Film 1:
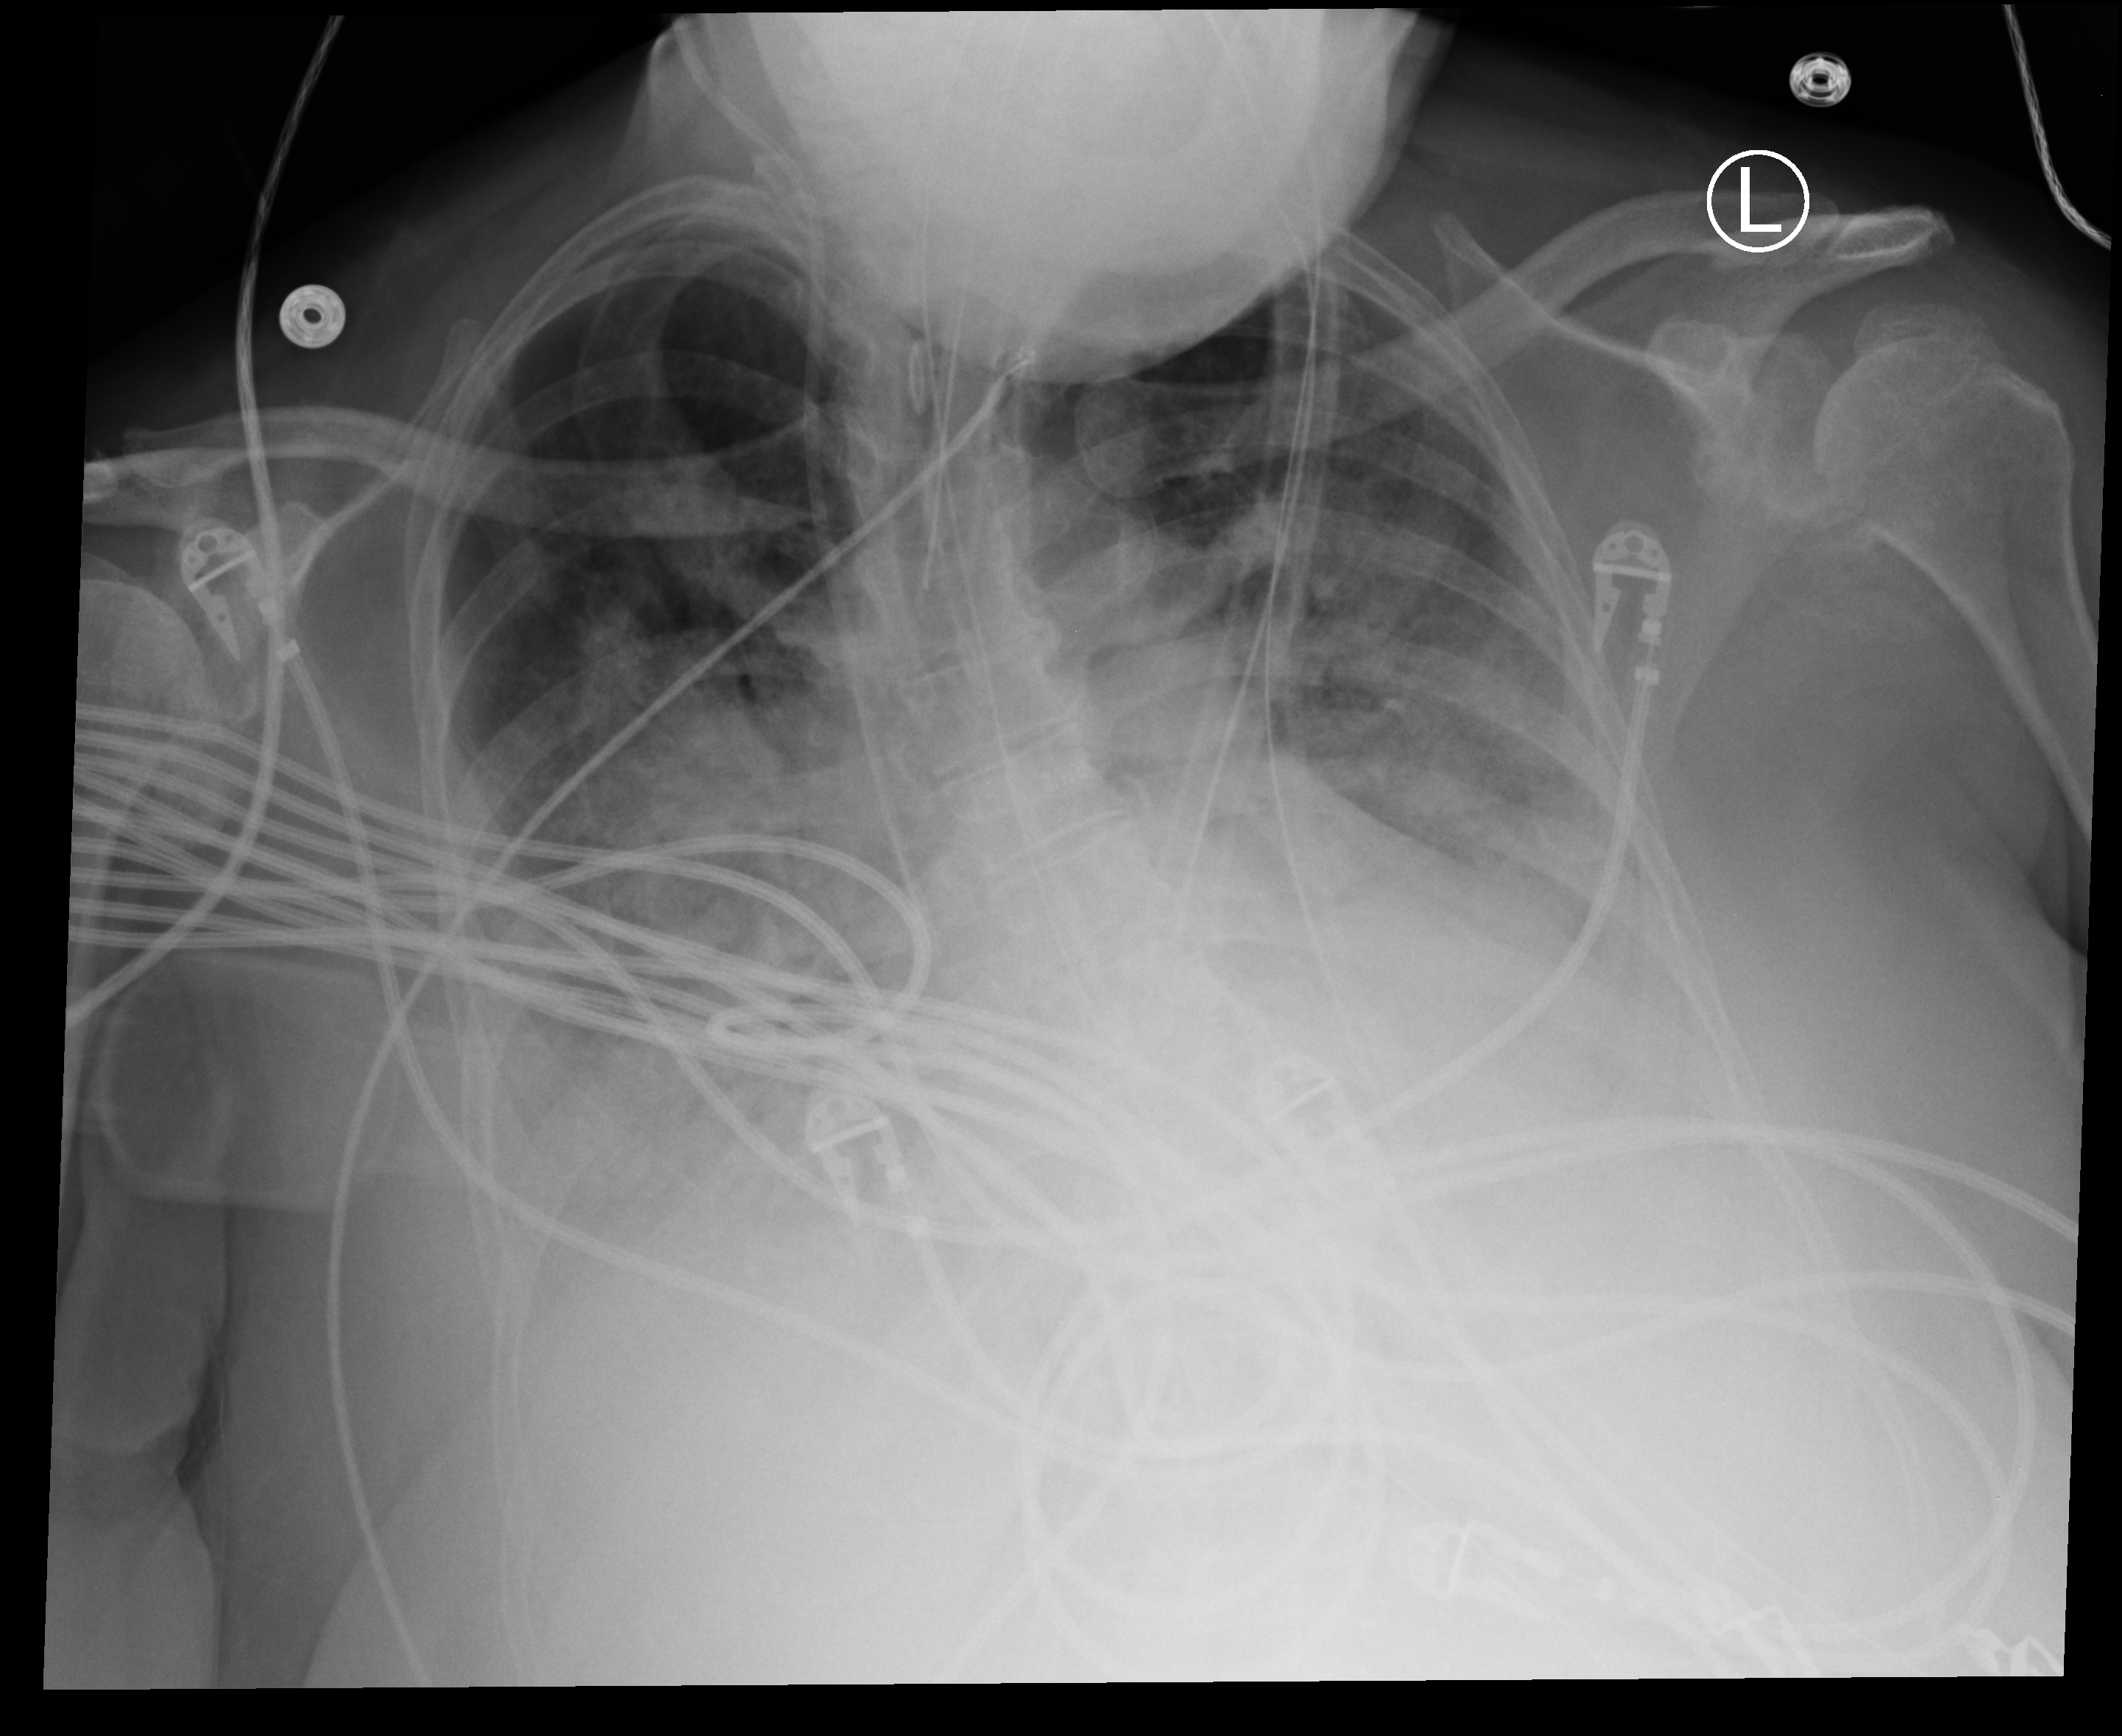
Chest X-ray, frontal view.
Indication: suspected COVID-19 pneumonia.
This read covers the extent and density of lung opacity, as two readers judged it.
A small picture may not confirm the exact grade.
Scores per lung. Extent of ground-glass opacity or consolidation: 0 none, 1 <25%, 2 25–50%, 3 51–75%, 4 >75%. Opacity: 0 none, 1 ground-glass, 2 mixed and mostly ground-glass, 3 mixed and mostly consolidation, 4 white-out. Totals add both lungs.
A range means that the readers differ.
Right lung extent 3–4, opacity 3; left lung extent 4, opacity 2. Mean totals: extent 7.5 of 8, opacity 5 of 8.
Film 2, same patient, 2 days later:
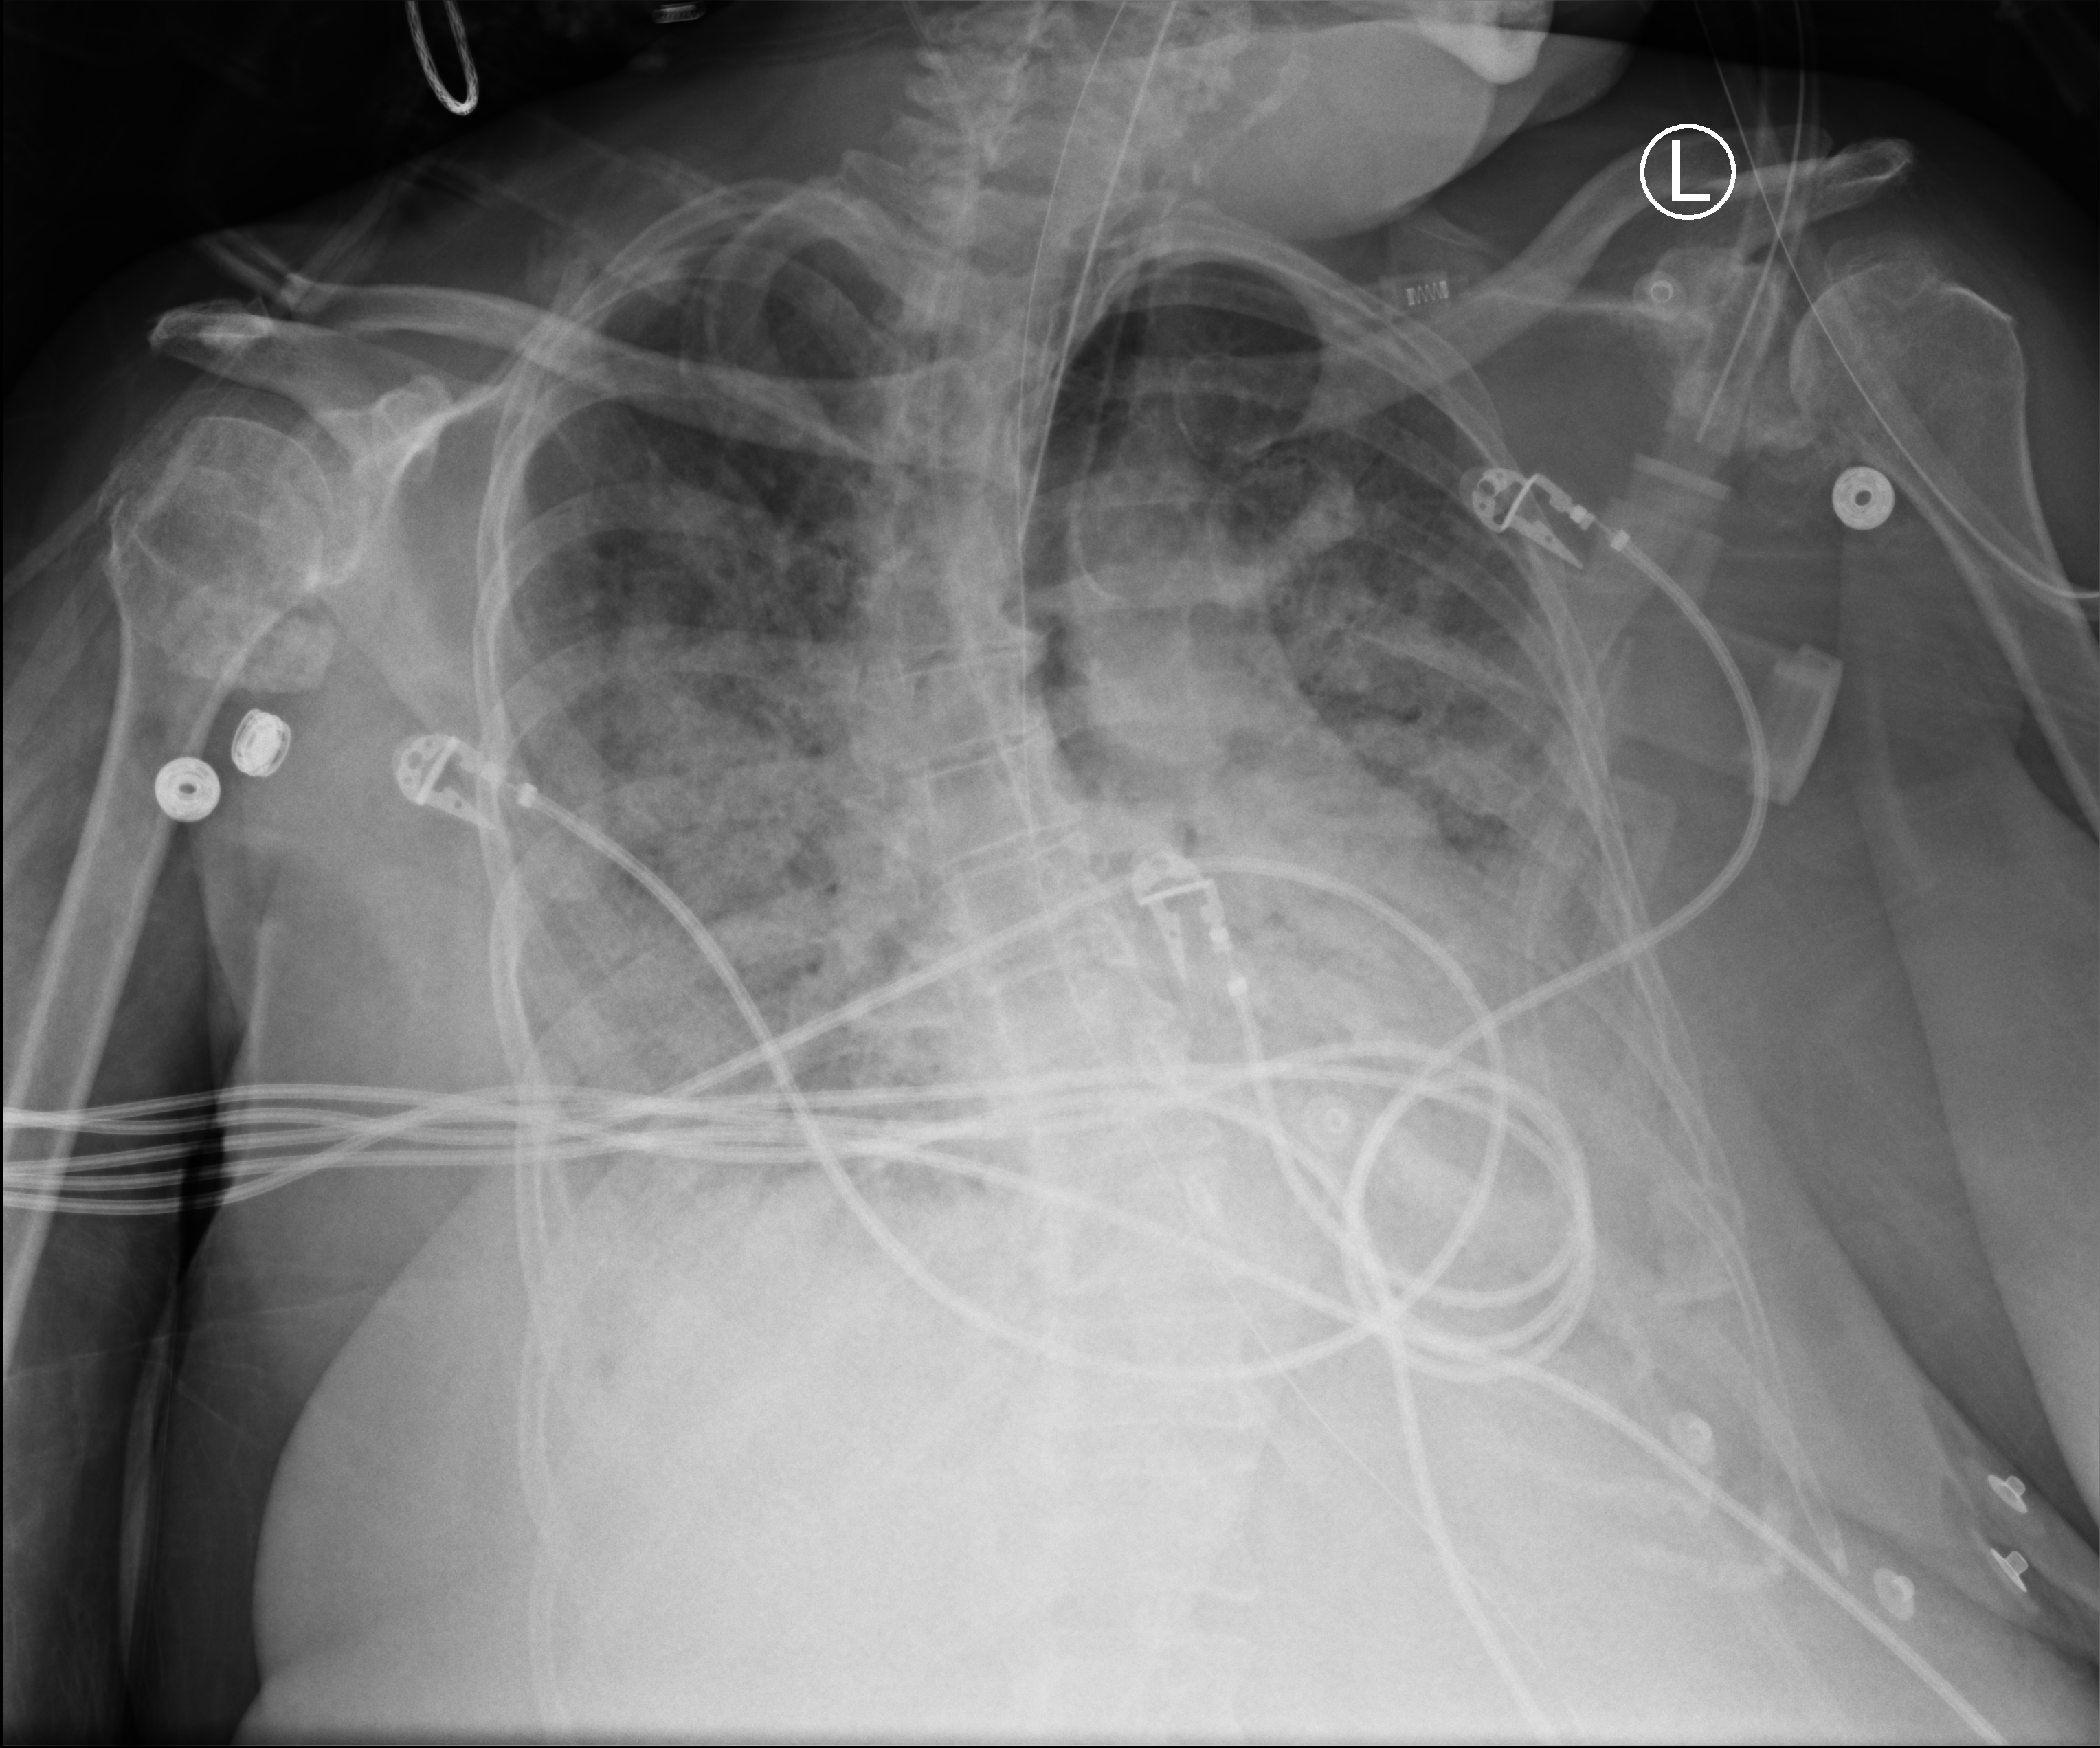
Right lung extent 3–4, opacity 3; left lung extent 4, opacity 3. Mean totals: extent 7.5 of 8, opacity 6 of 8.
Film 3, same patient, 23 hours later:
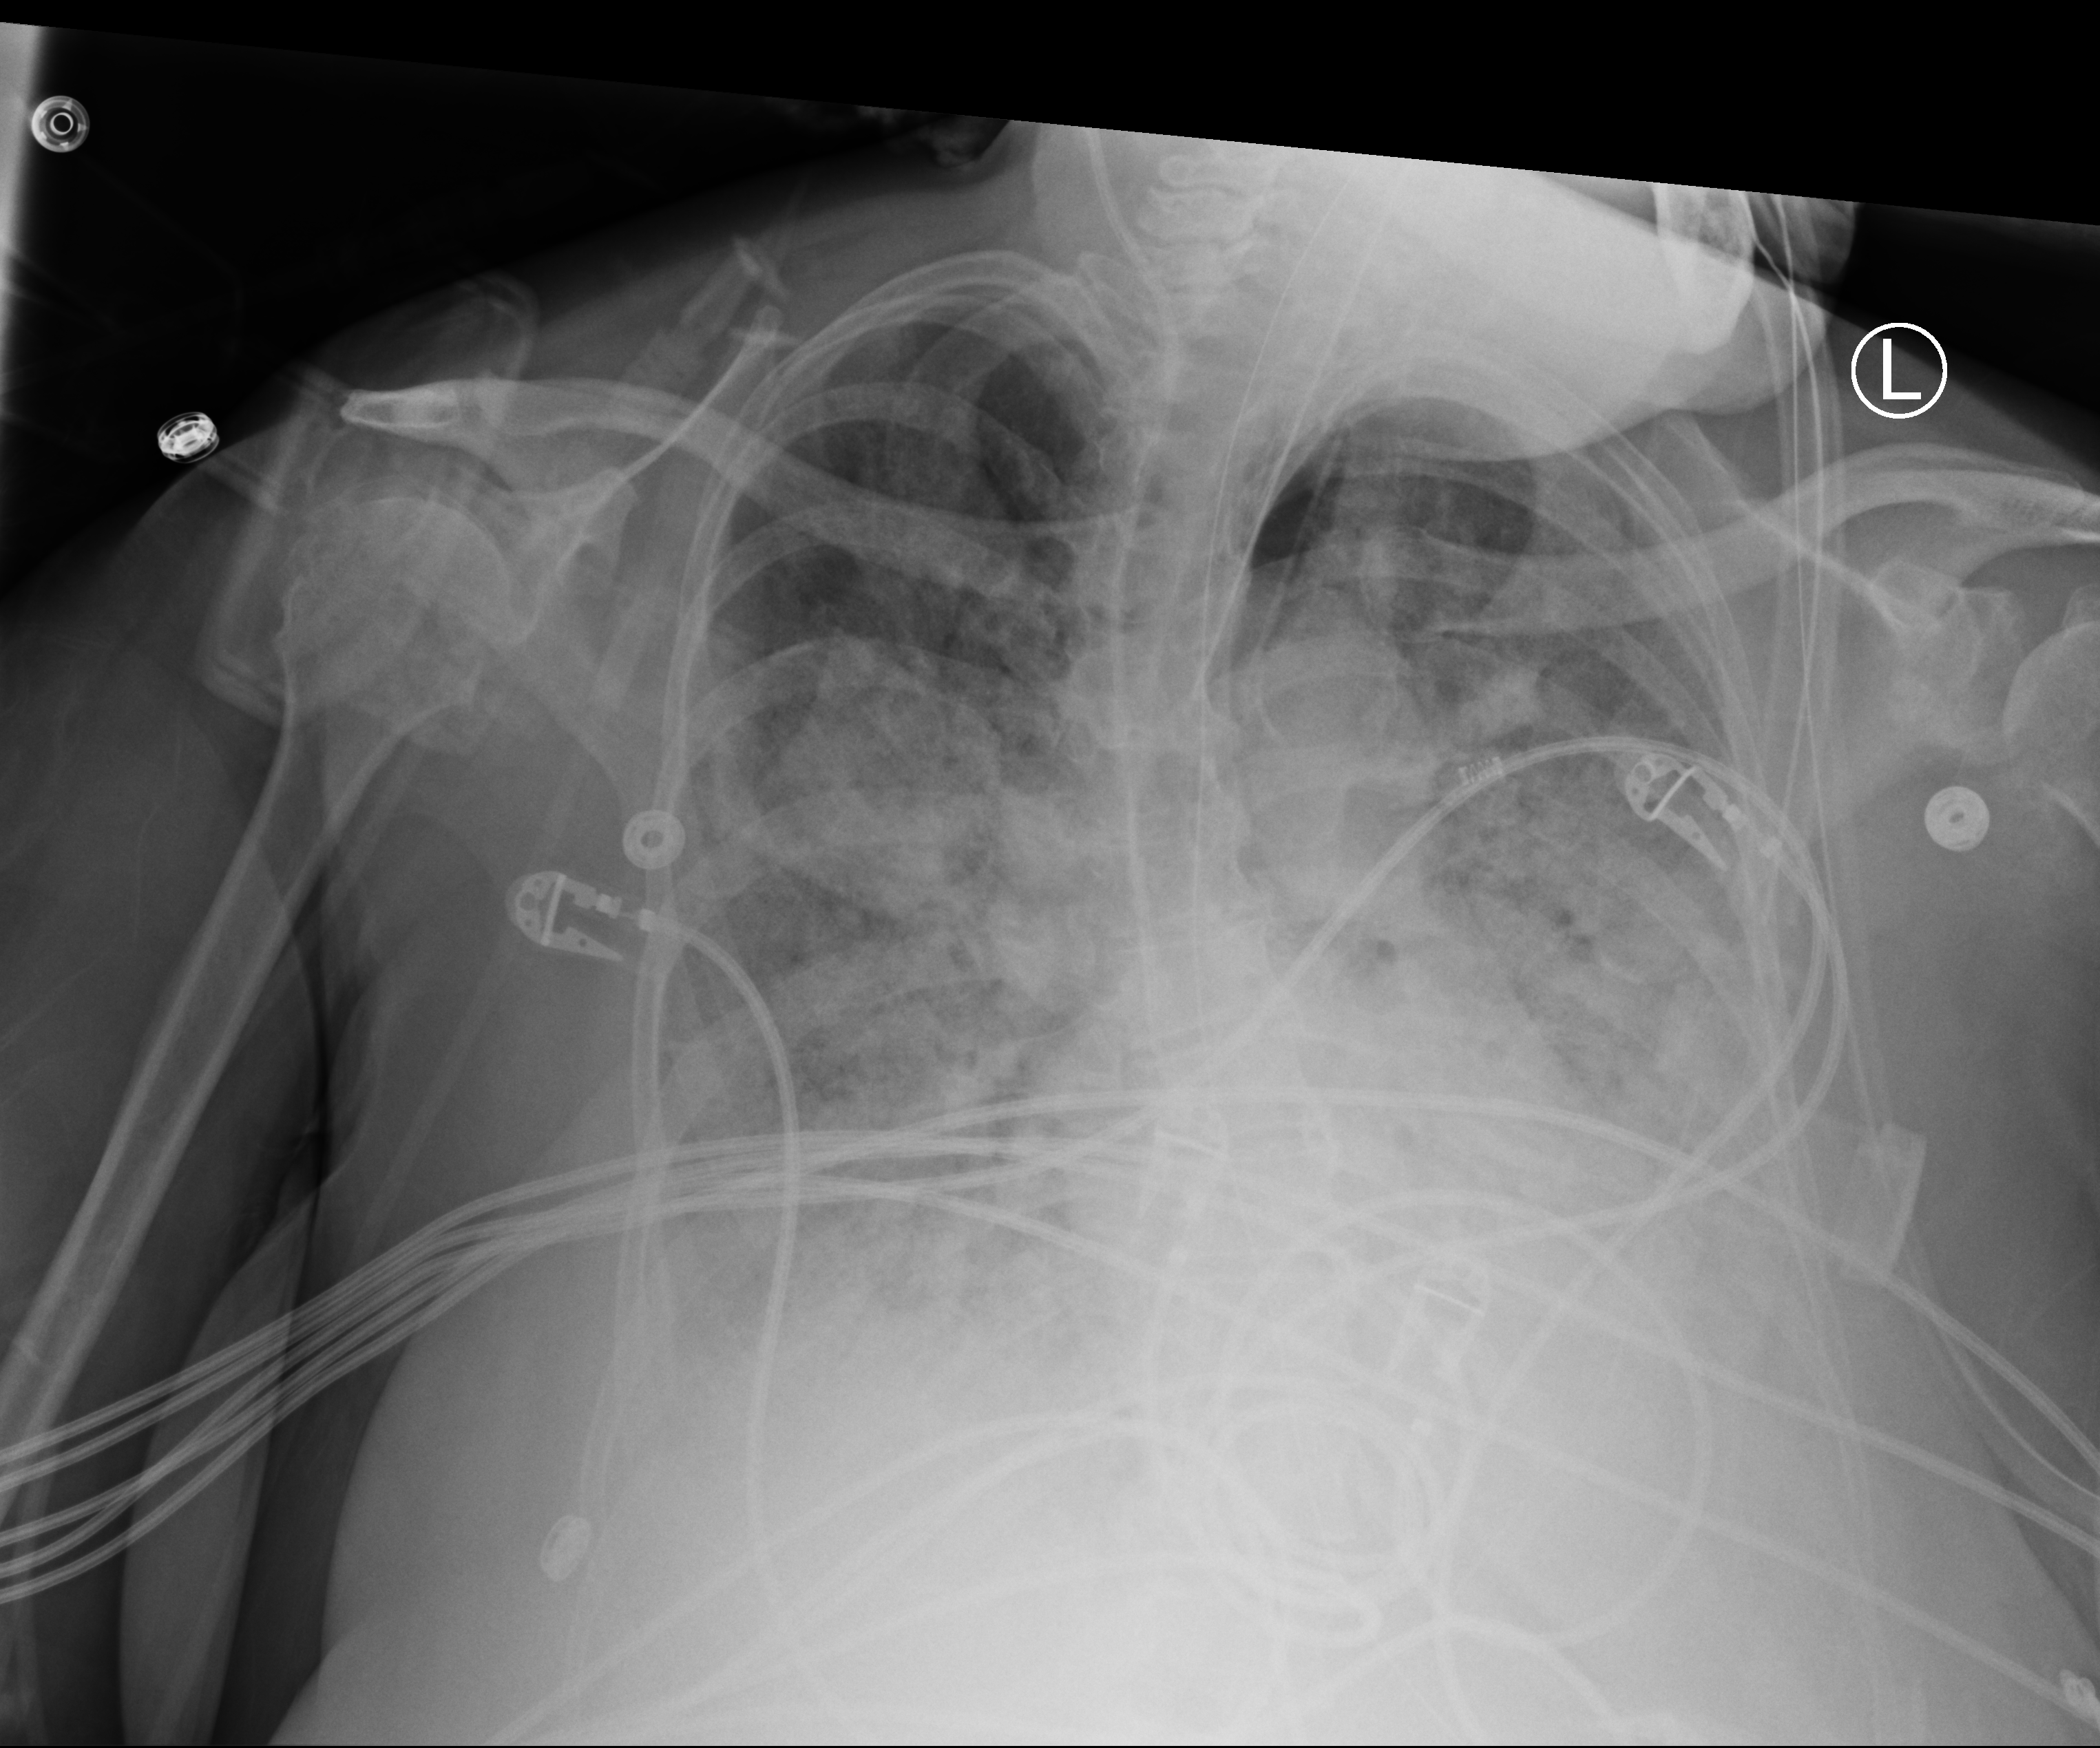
Right lung extent 3–4, opacity 3; left lung extent 4, opacity 3. Mean totals: extent 7.5 of 8, opacity 6 of 8.
Mean total extent is 7.5 of 8 on both the first and the last film.